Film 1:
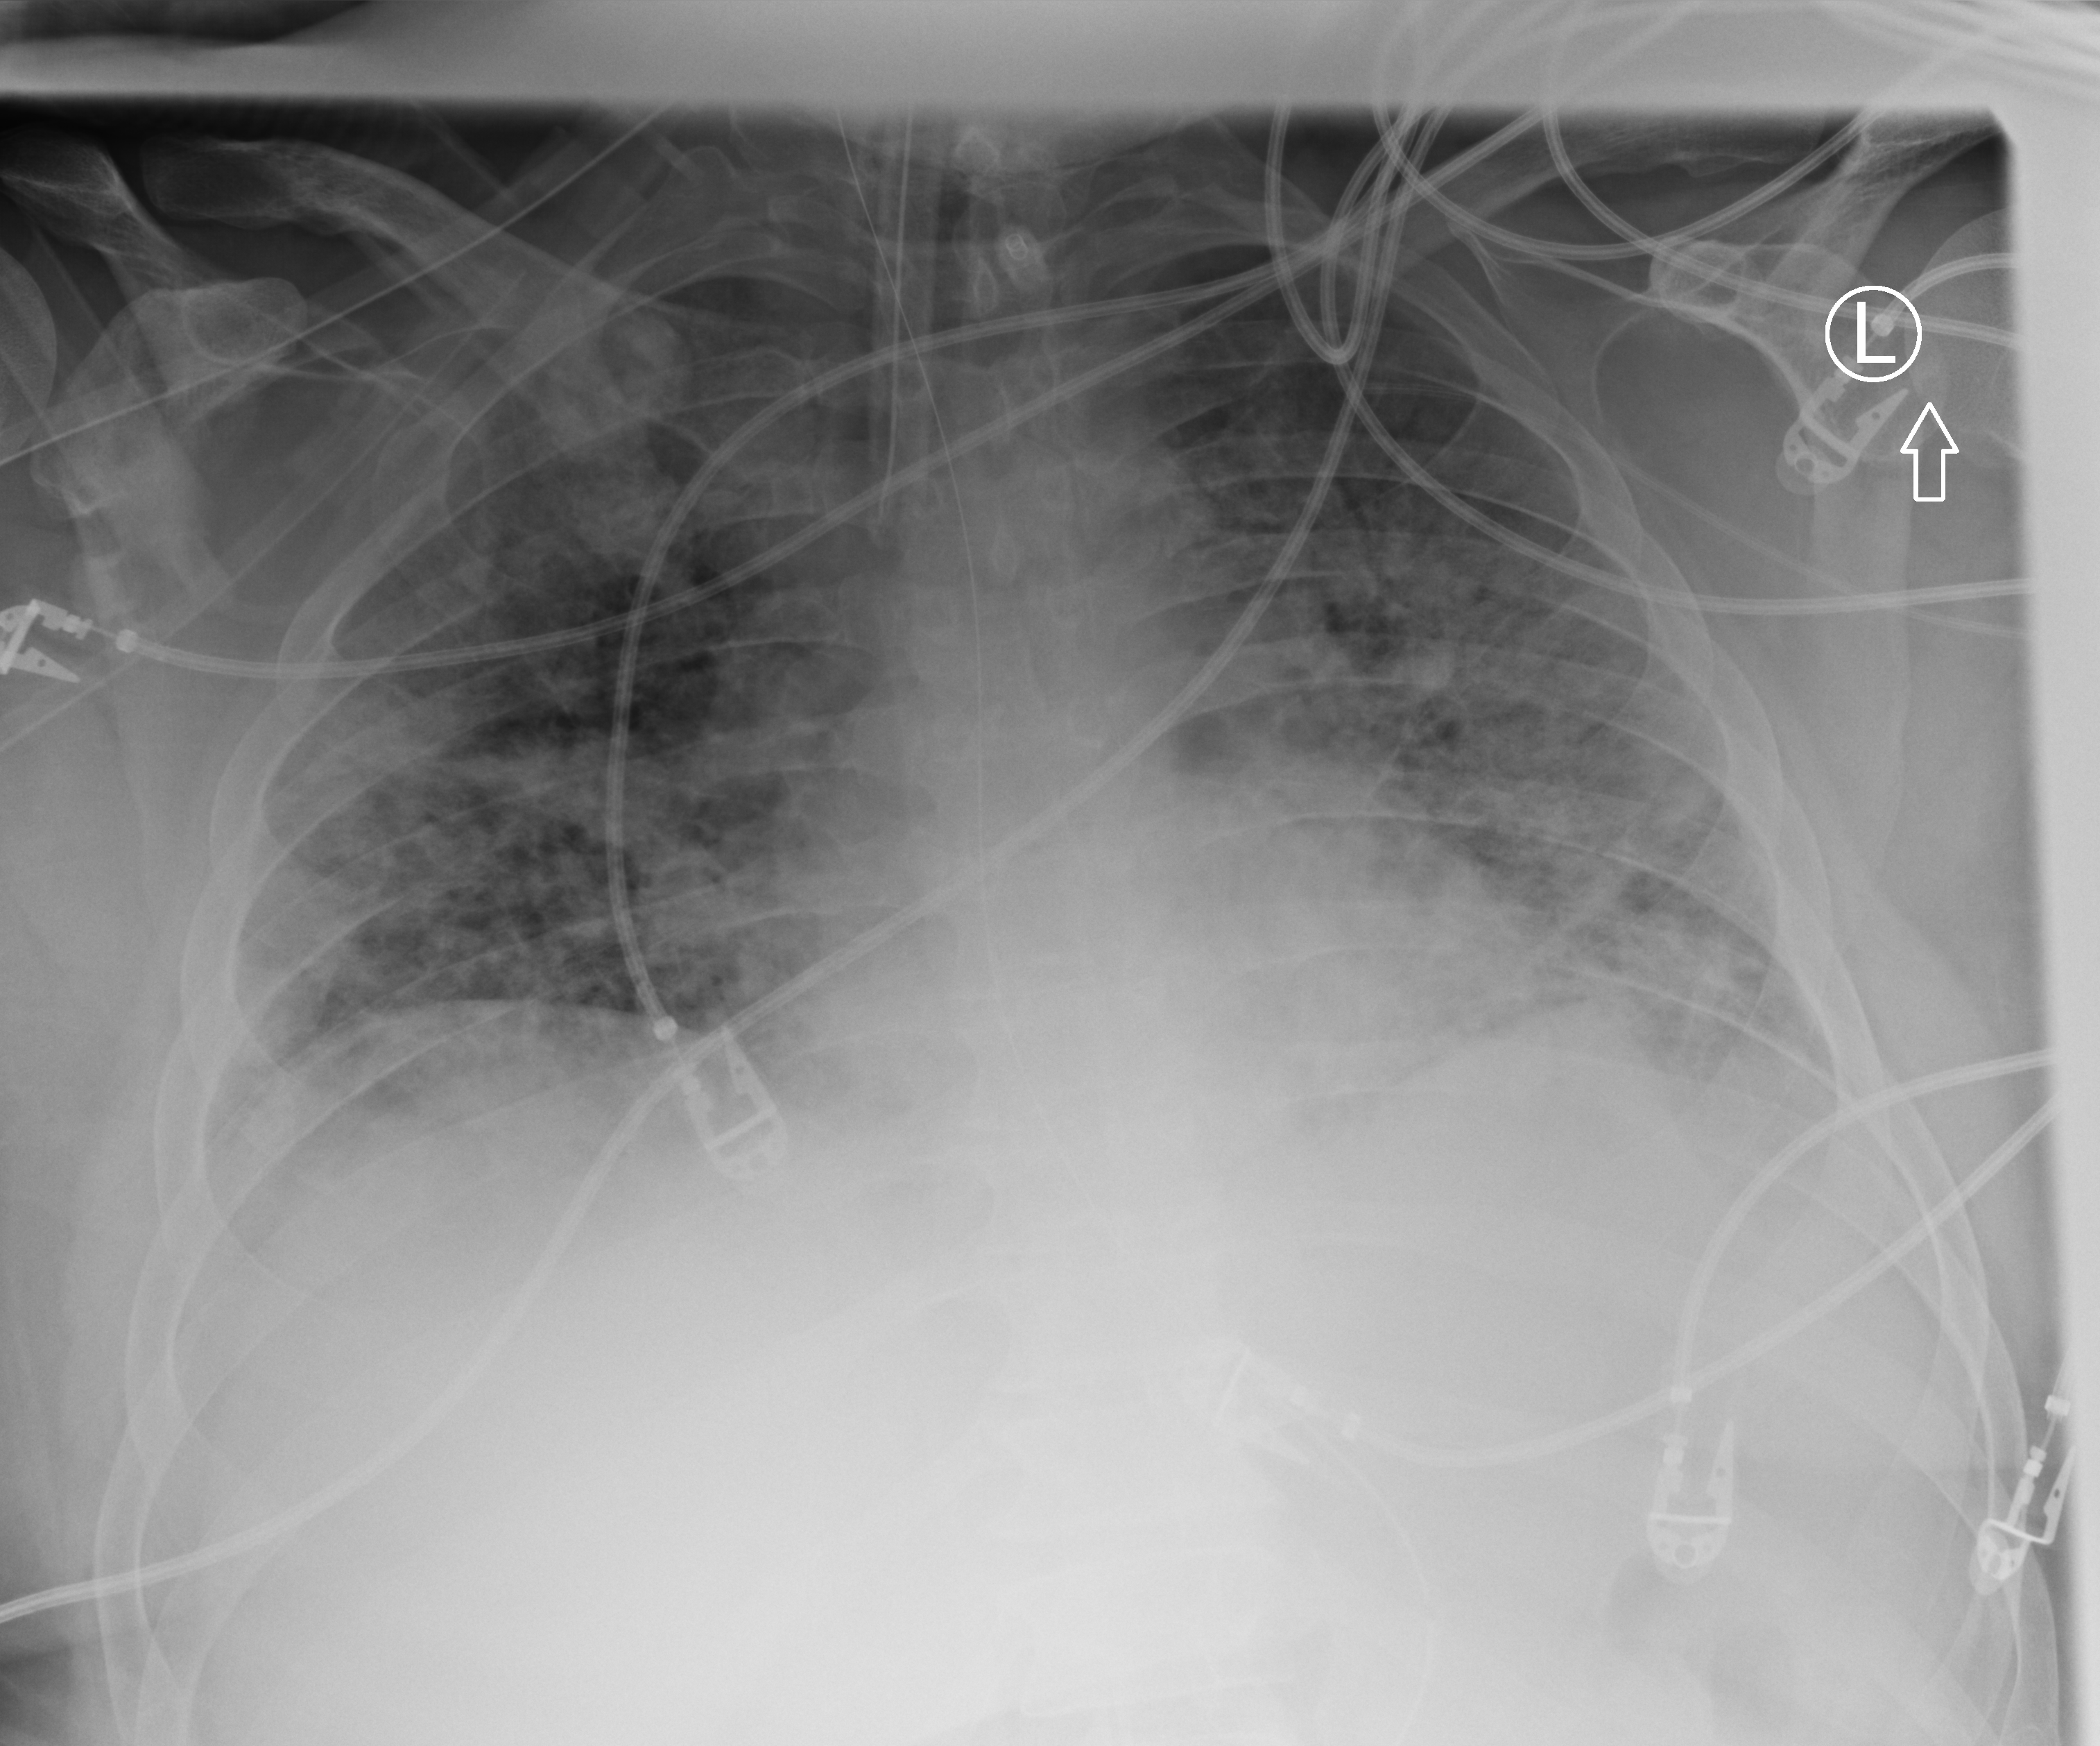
Frontal chest radiograph.
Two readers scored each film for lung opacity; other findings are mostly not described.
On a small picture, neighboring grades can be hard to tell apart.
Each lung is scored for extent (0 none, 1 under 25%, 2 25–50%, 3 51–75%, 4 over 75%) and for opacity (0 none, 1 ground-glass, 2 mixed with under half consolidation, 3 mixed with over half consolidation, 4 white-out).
Reader 1: extent right 4, left 4 (total 8); opacity right 3, left 3 (total 6).
Reader 2: extent right 4, left 4 (total 8); opacity right 3, left 3 (total 6).
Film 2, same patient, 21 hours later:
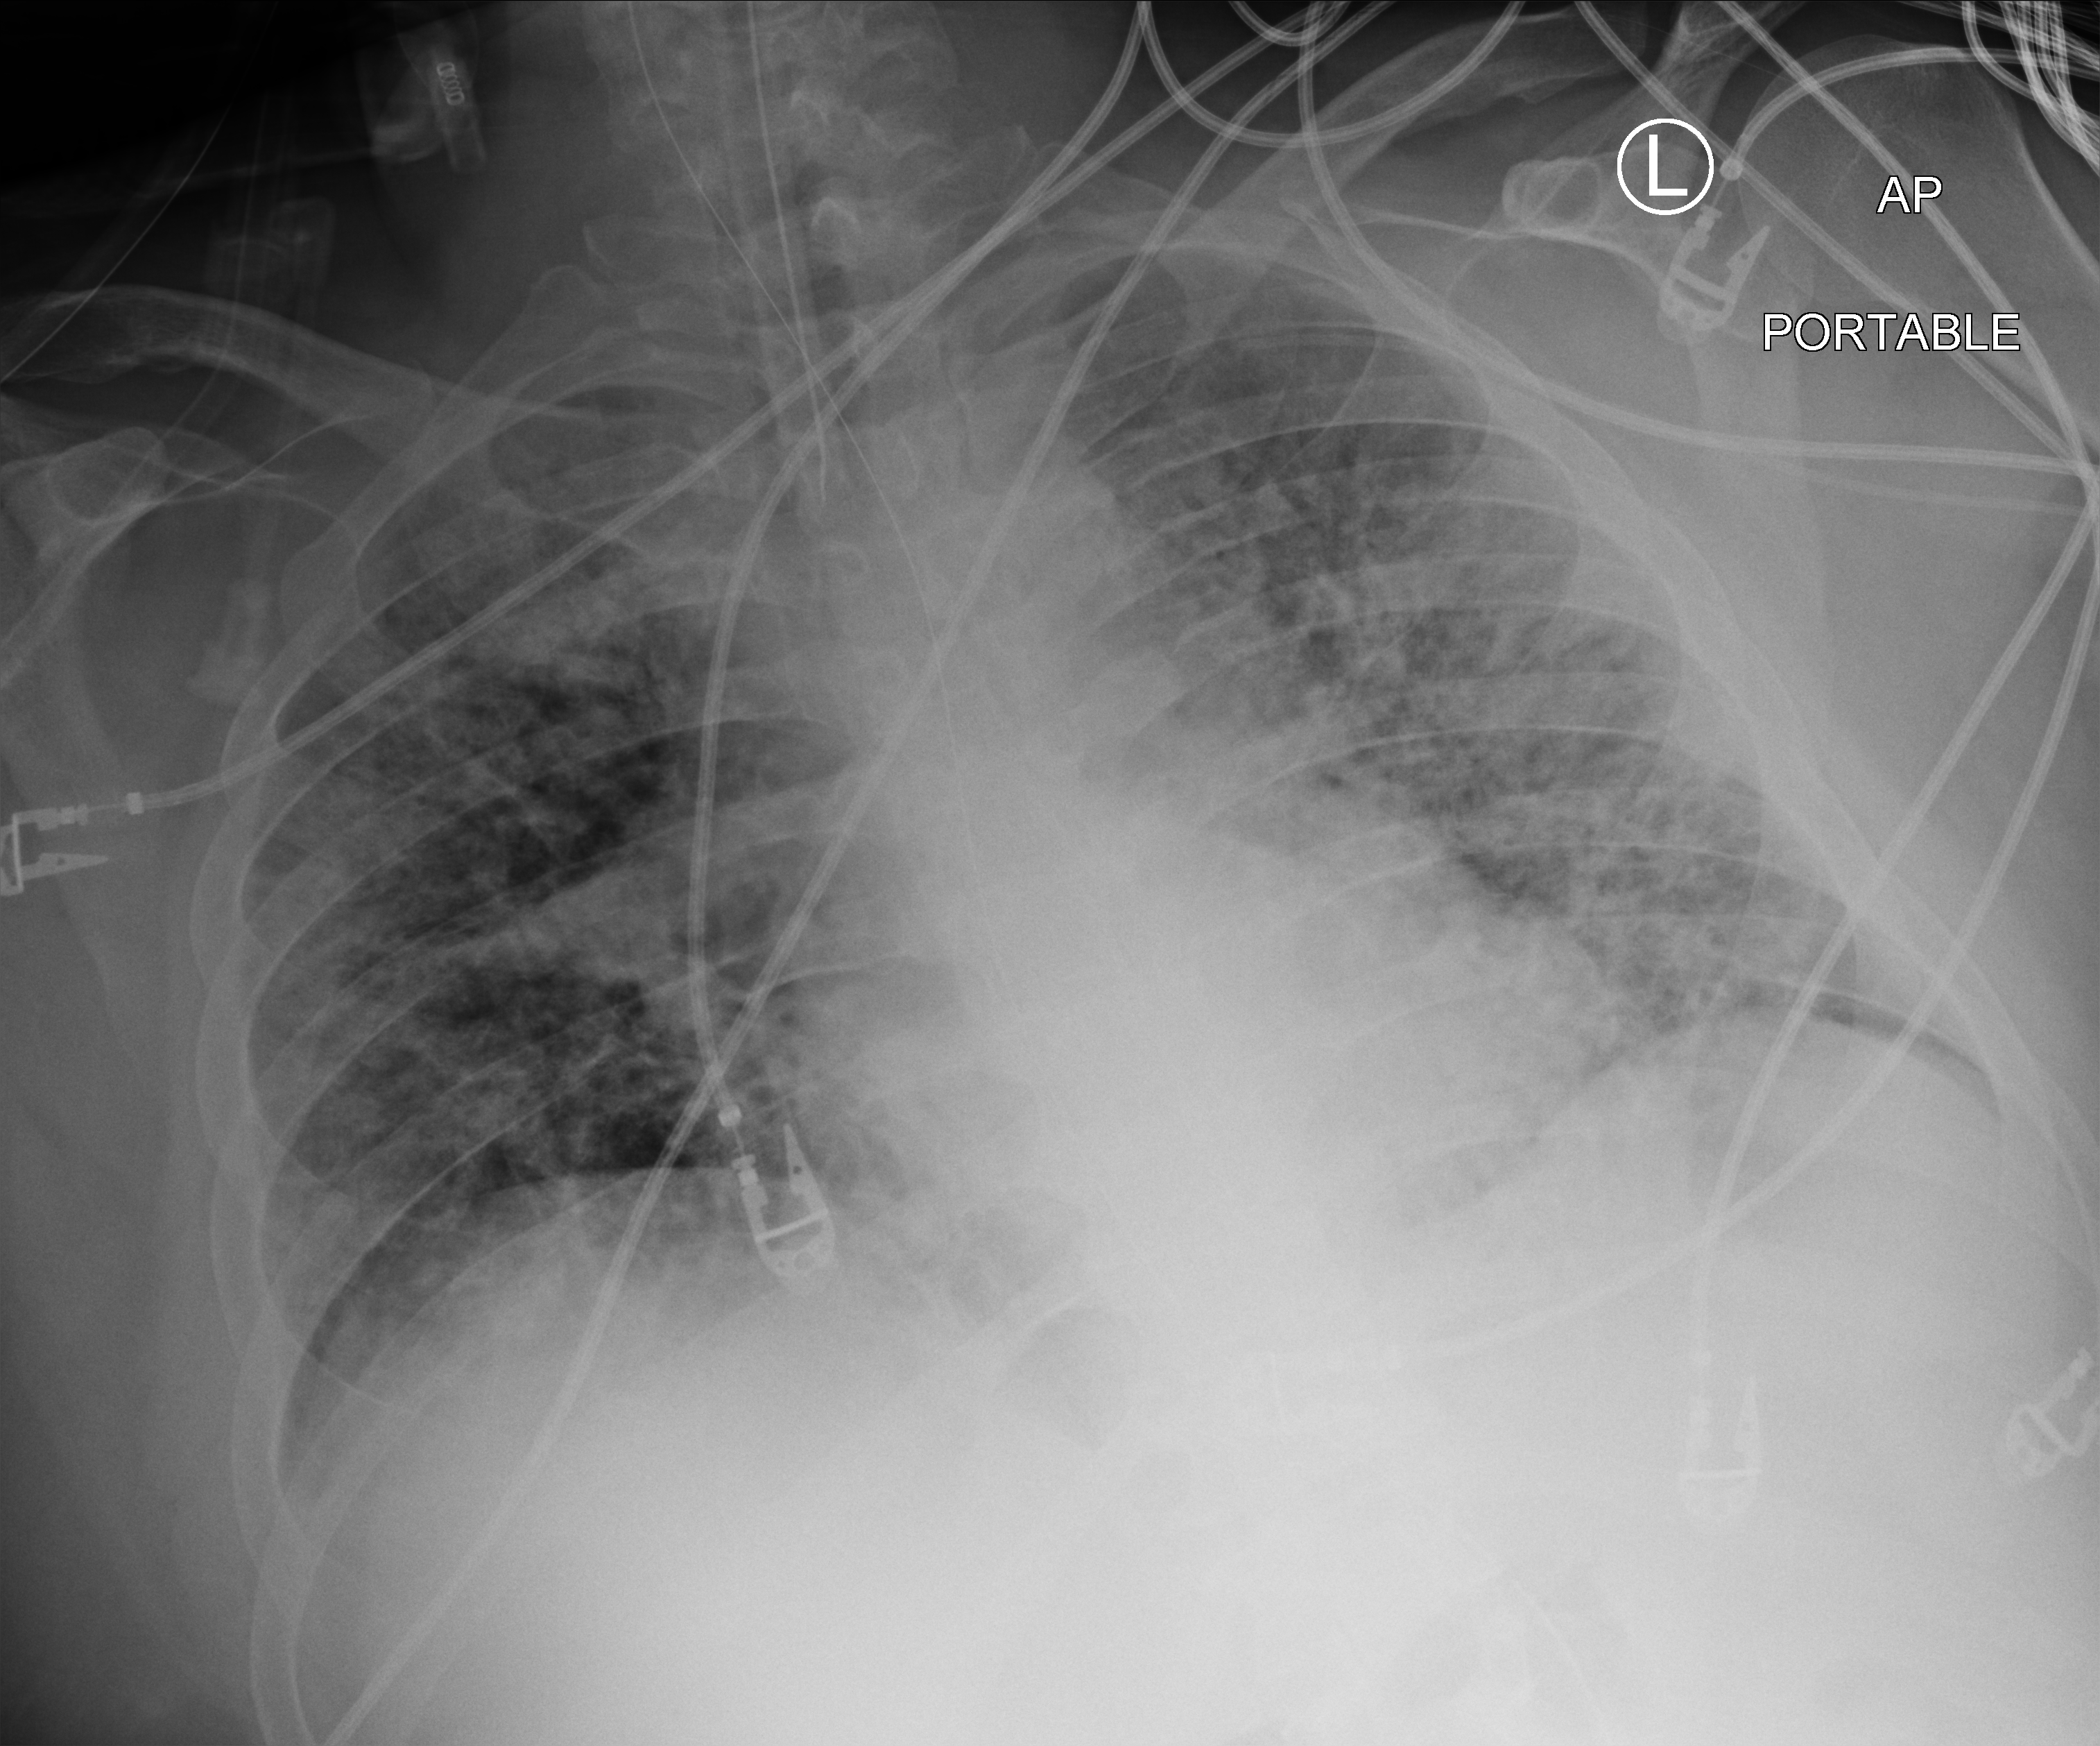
Reader 1: extent right 4, left 4 (total 8); opacity right 2, left 3 (total 5).
Reader 2: extent right 4, left 4 (total 8); opacity right 2, left 3 (total 5).
Mean total extent is 8 of 8 on both the first and the last film.